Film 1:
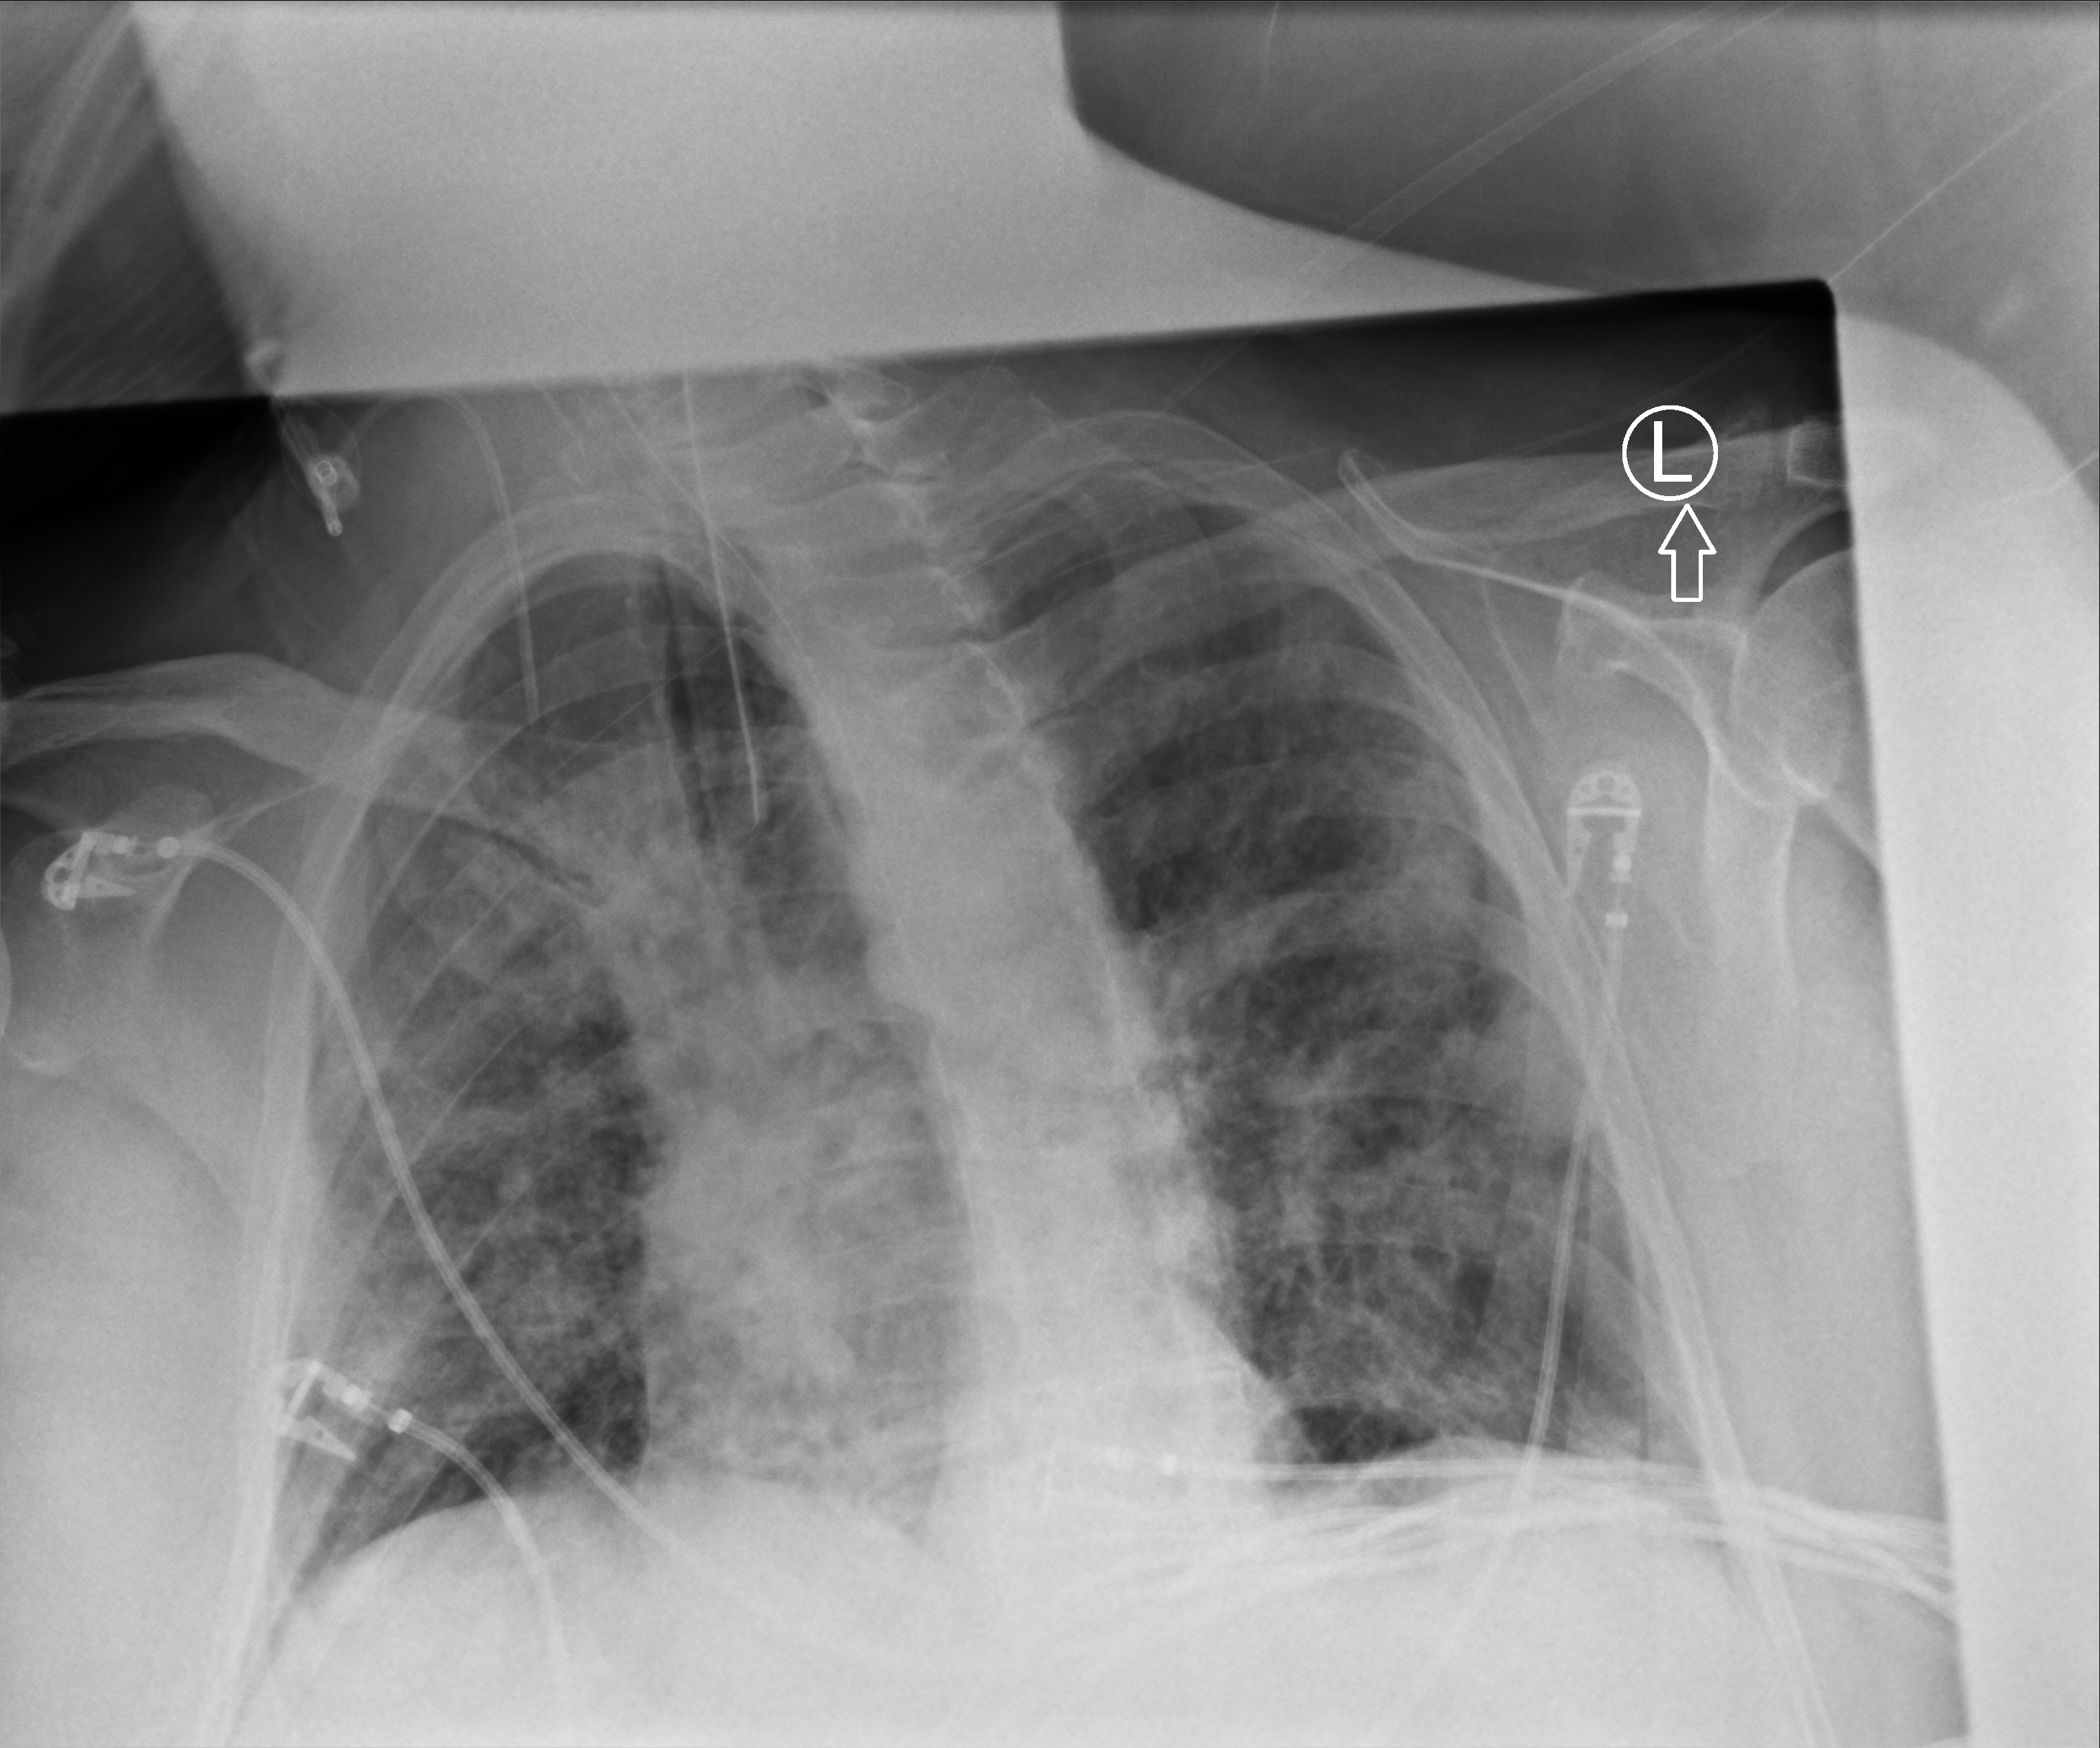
Chest X-ray, frontal view.
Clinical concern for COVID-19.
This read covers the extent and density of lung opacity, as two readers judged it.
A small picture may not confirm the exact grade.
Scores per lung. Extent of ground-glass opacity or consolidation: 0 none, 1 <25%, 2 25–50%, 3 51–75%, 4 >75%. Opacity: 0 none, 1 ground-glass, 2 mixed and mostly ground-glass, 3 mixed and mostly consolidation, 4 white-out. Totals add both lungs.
{"reads": [{"right_extent": 4, "right_opacity": 2, "left_extent": 3, "left_opacity": 2}, {"right_extent": 4, "right_opacity": 2, "left_extent": 3, "left_opacity": 2}]}
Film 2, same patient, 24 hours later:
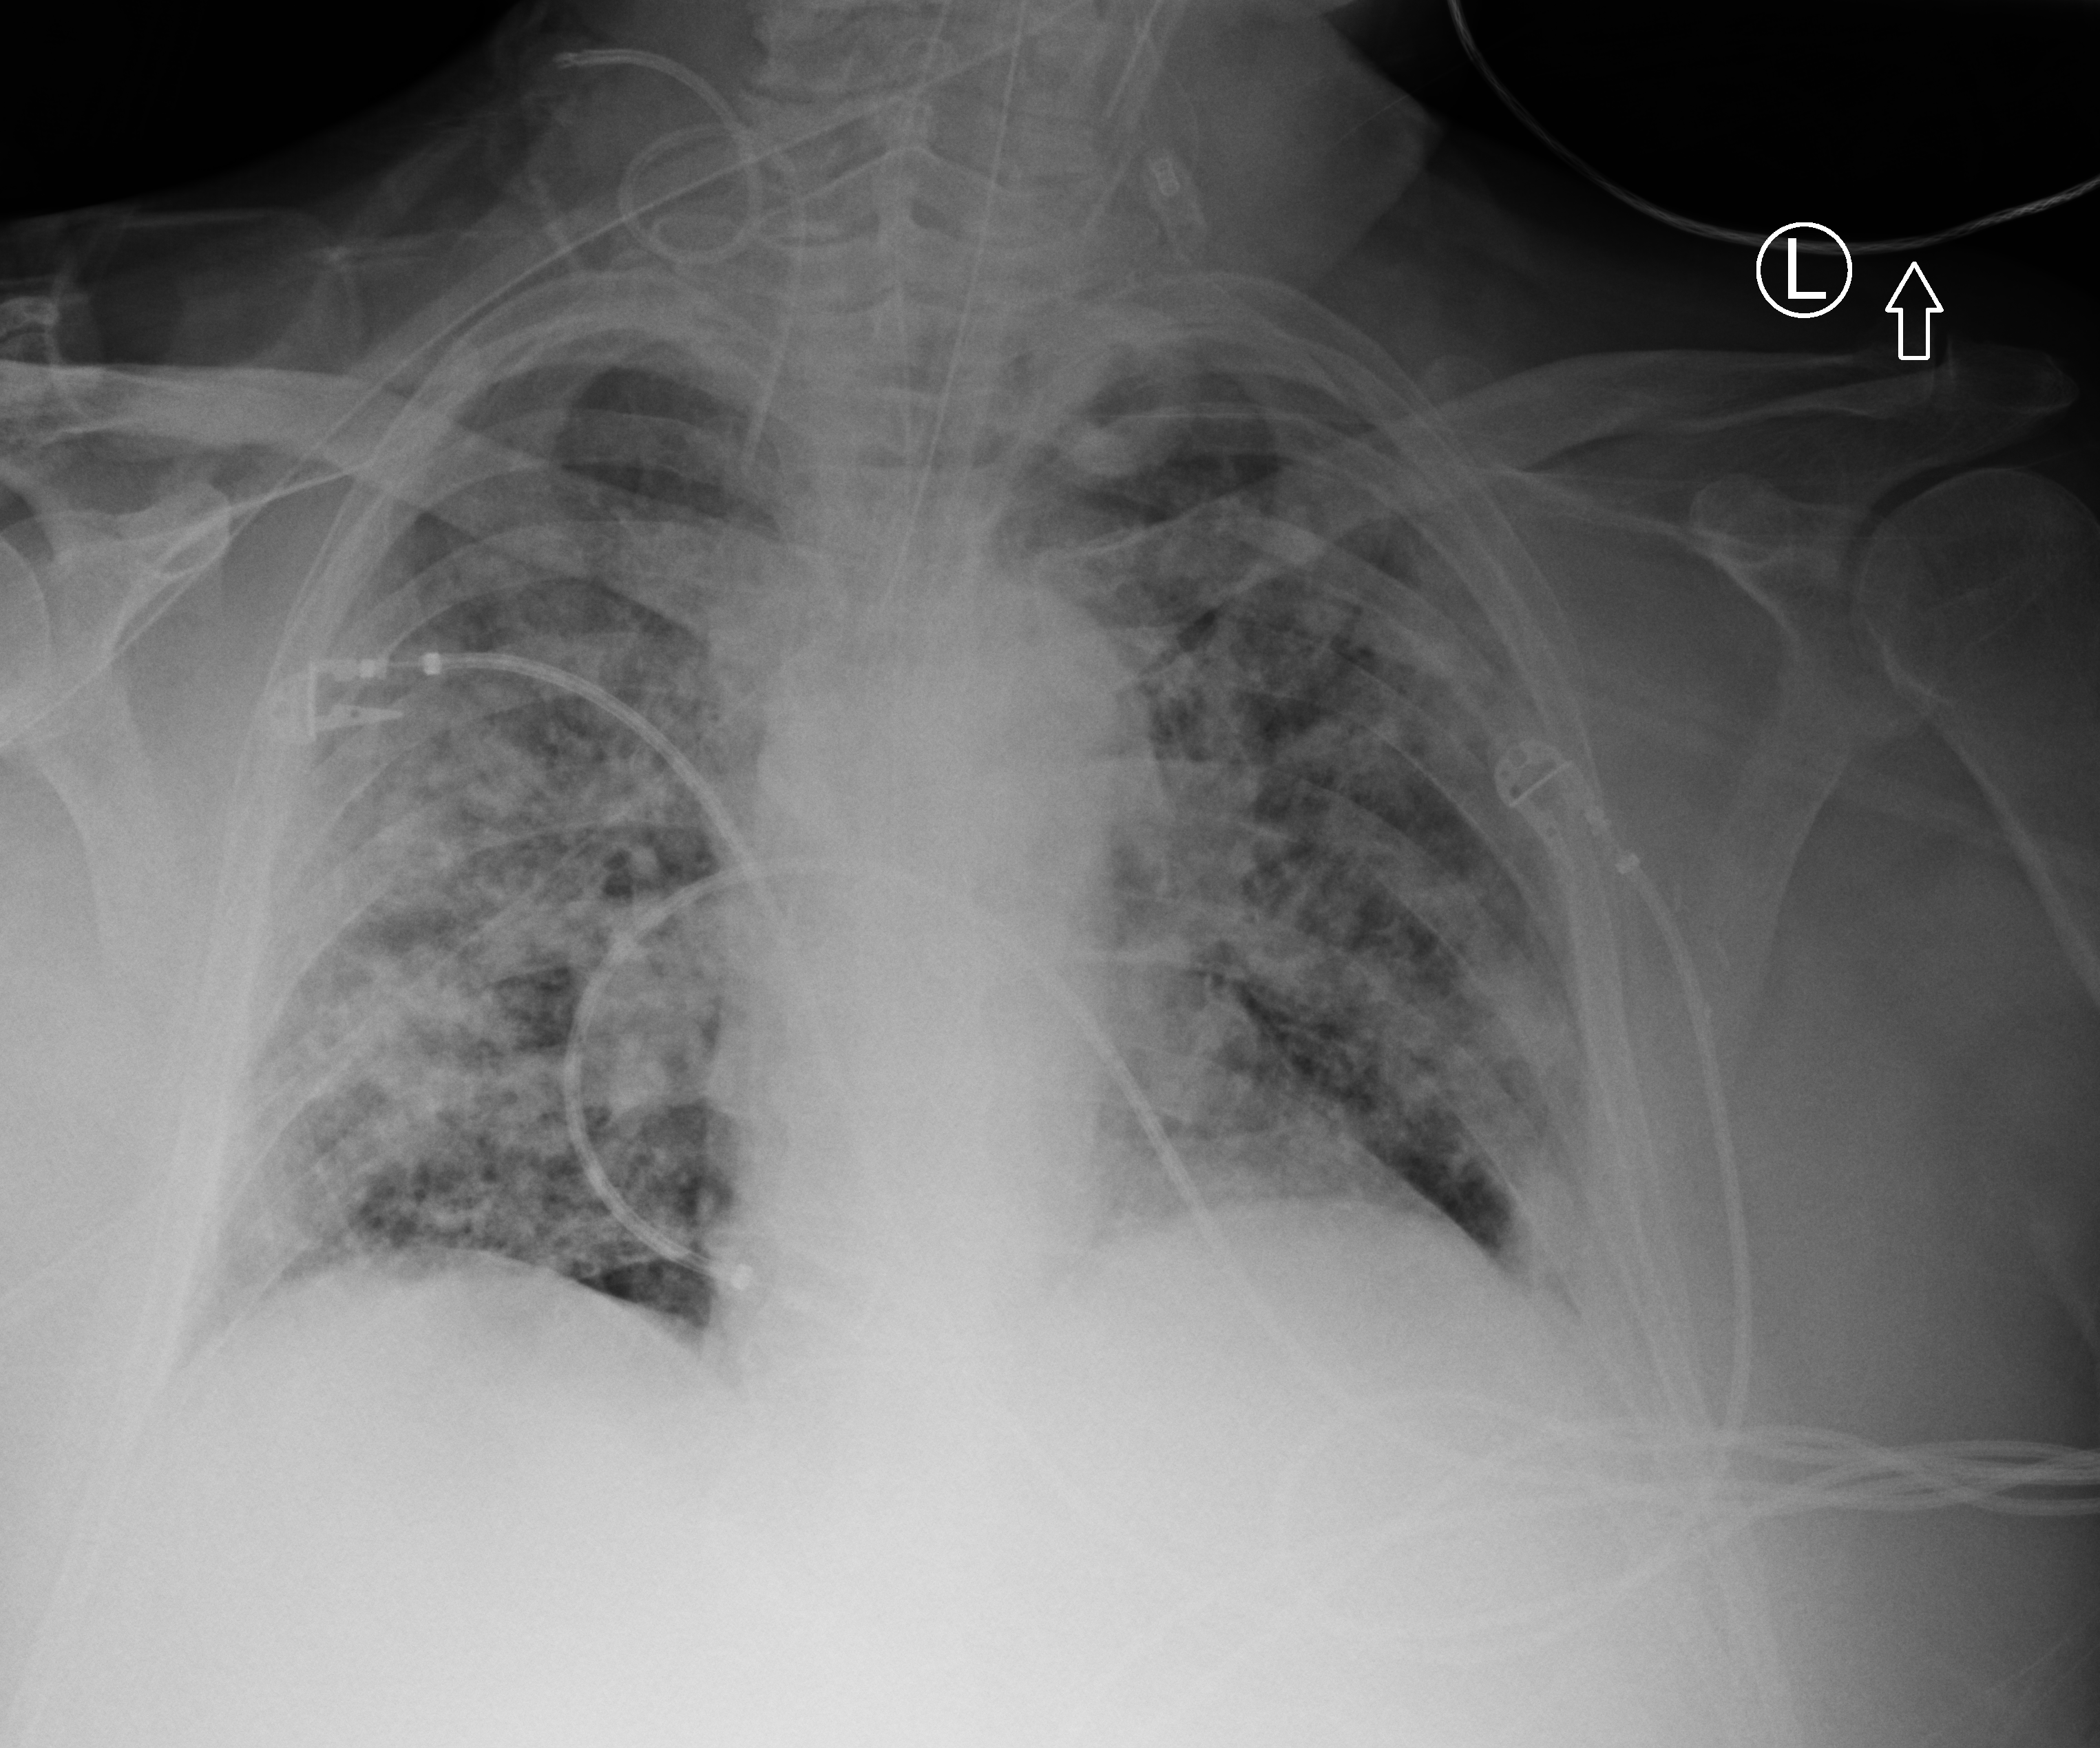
{"reads": [{"right_extent": 4, "right_opacity": 3, "left_extent": 4, "left_opacity": 3}, {"right_extent": 4, "right_opacity": 3, "left_extent": 4, "left_opacity": 3}]}
Mean total extent rose from 7 of 8 on the first film to 8 on the last.